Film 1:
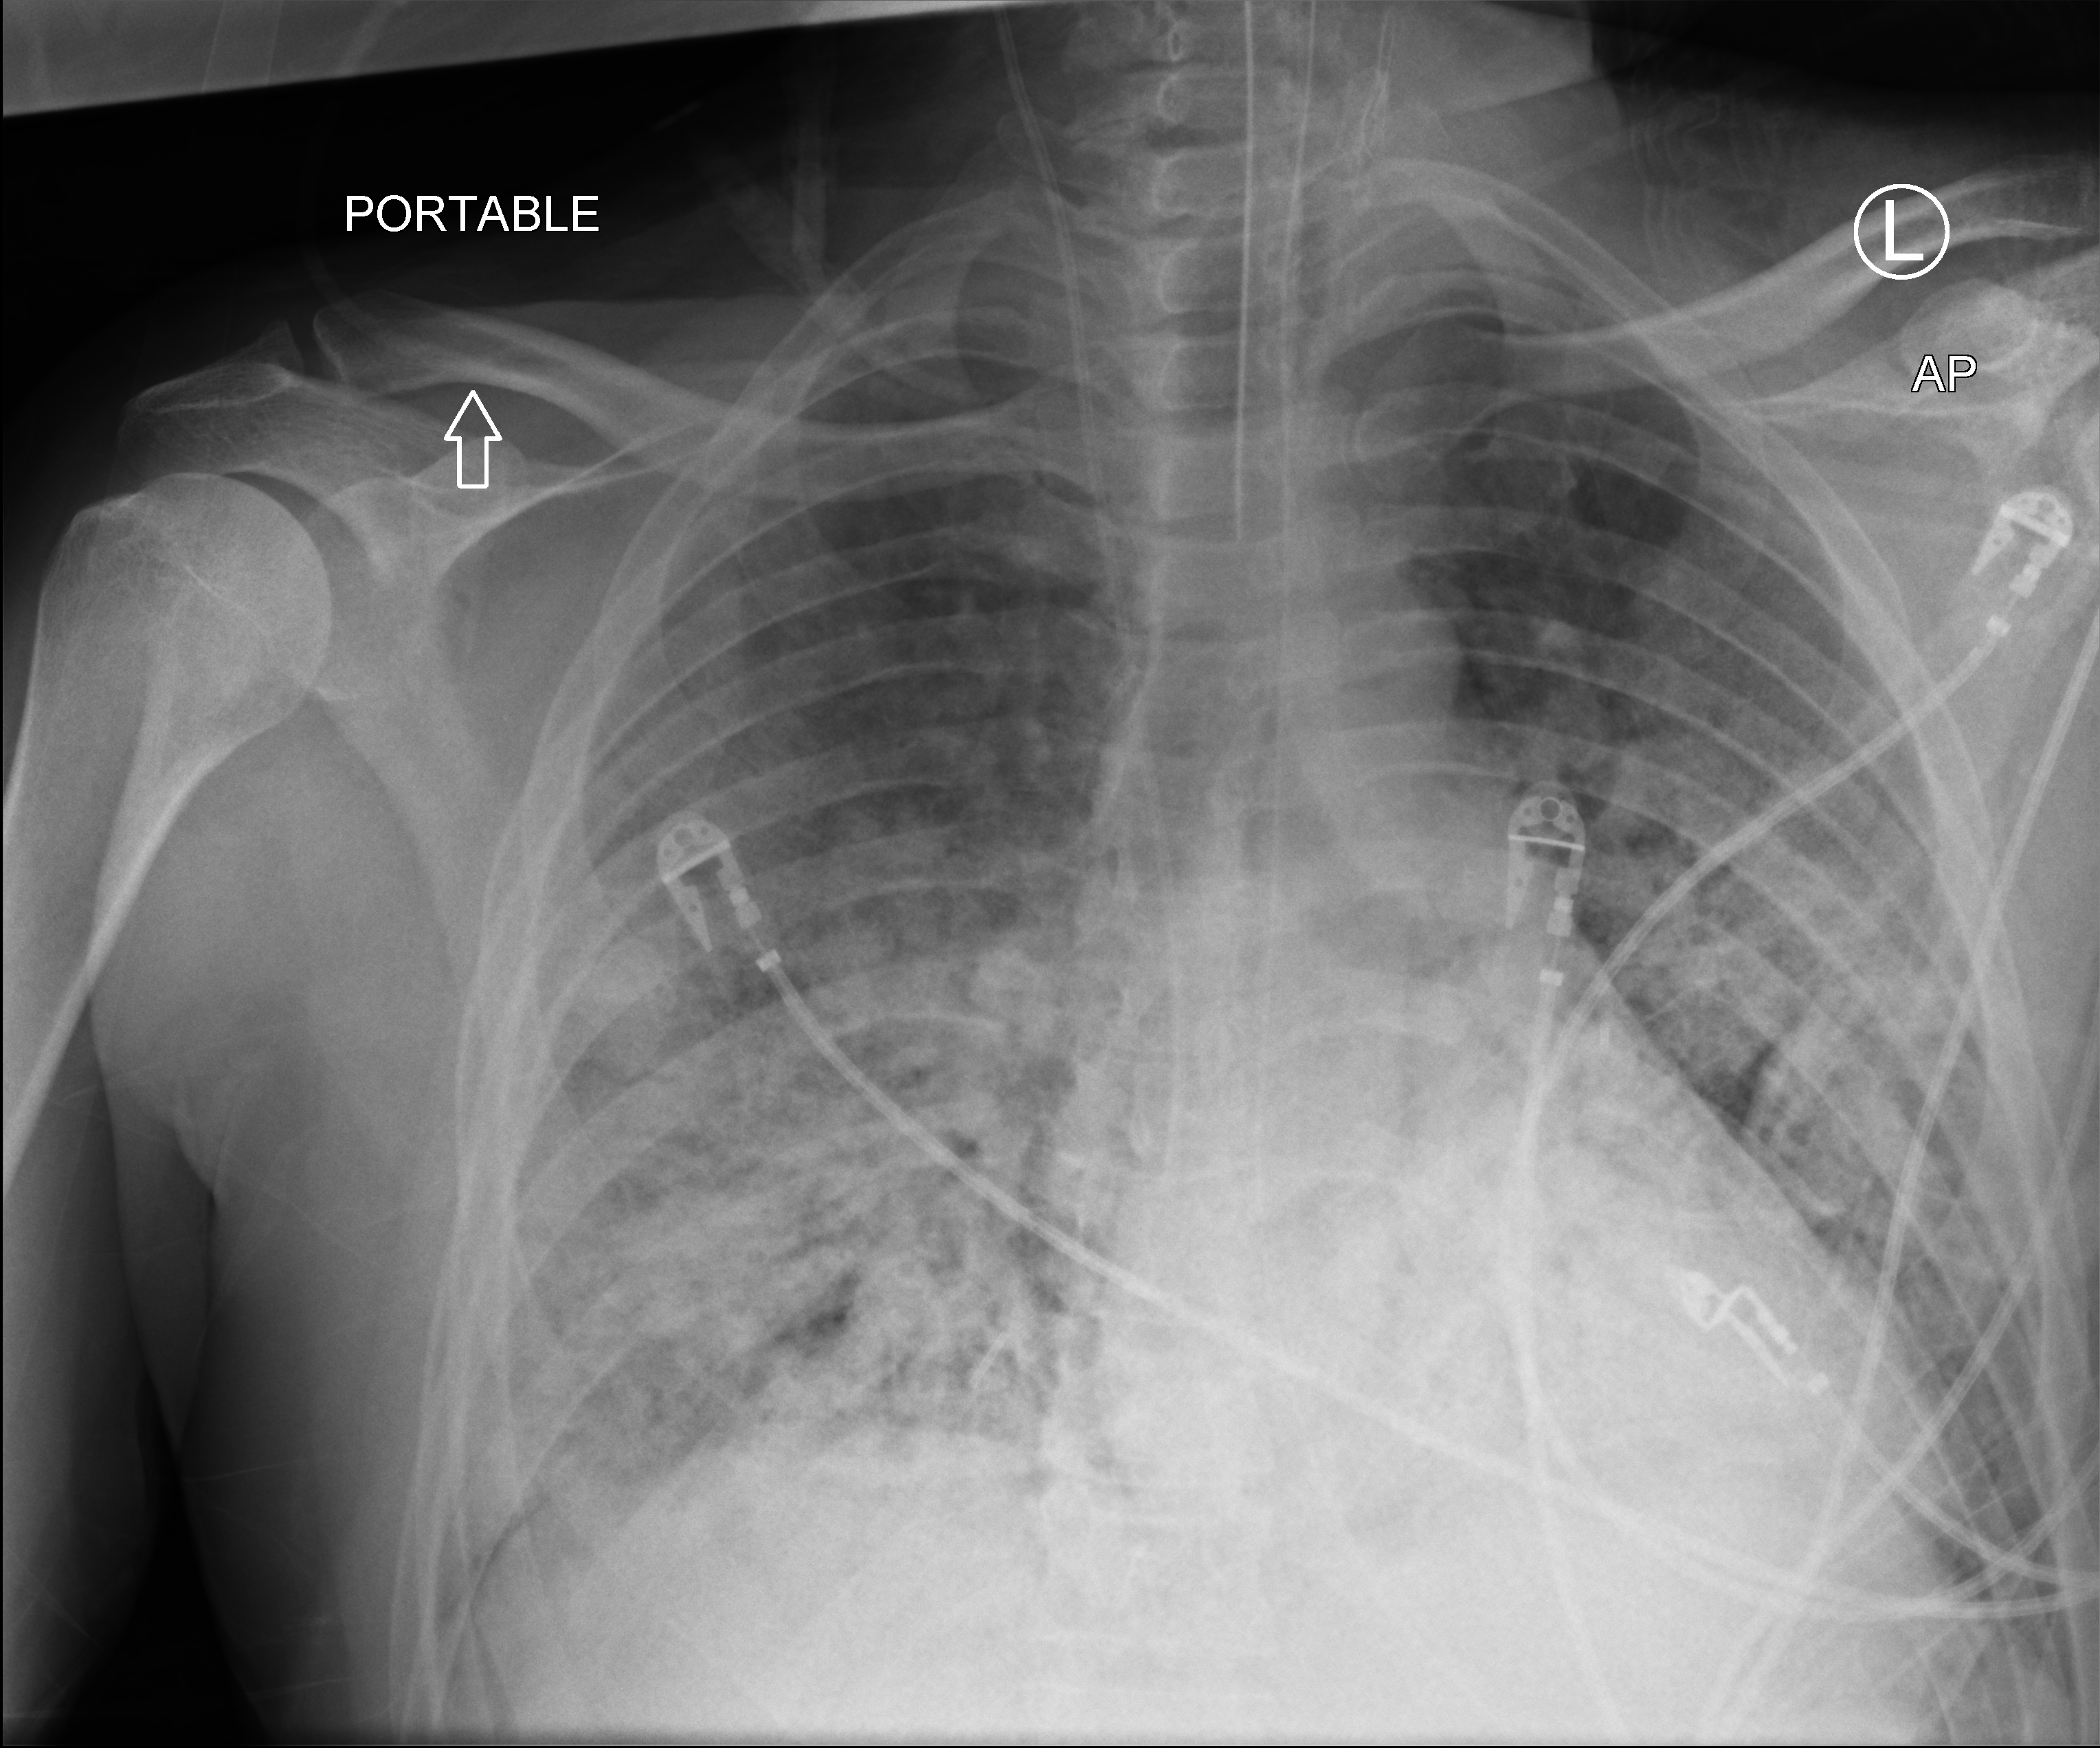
Chest X-ray, frontal view.
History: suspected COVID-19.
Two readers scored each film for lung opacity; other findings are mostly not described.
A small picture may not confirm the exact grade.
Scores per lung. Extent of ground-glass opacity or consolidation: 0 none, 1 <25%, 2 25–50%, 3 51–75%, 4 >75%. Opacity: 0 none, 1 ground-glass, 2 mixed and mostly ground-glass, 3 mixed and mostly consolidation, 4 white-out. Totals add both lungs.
Reader 1: extent right 3, left 3 (total 6); opacity right 3, left 3 (total 6).
Reader 2: extent right 3, left 3 (total 6); opacity right 3, left 3 (total 6).
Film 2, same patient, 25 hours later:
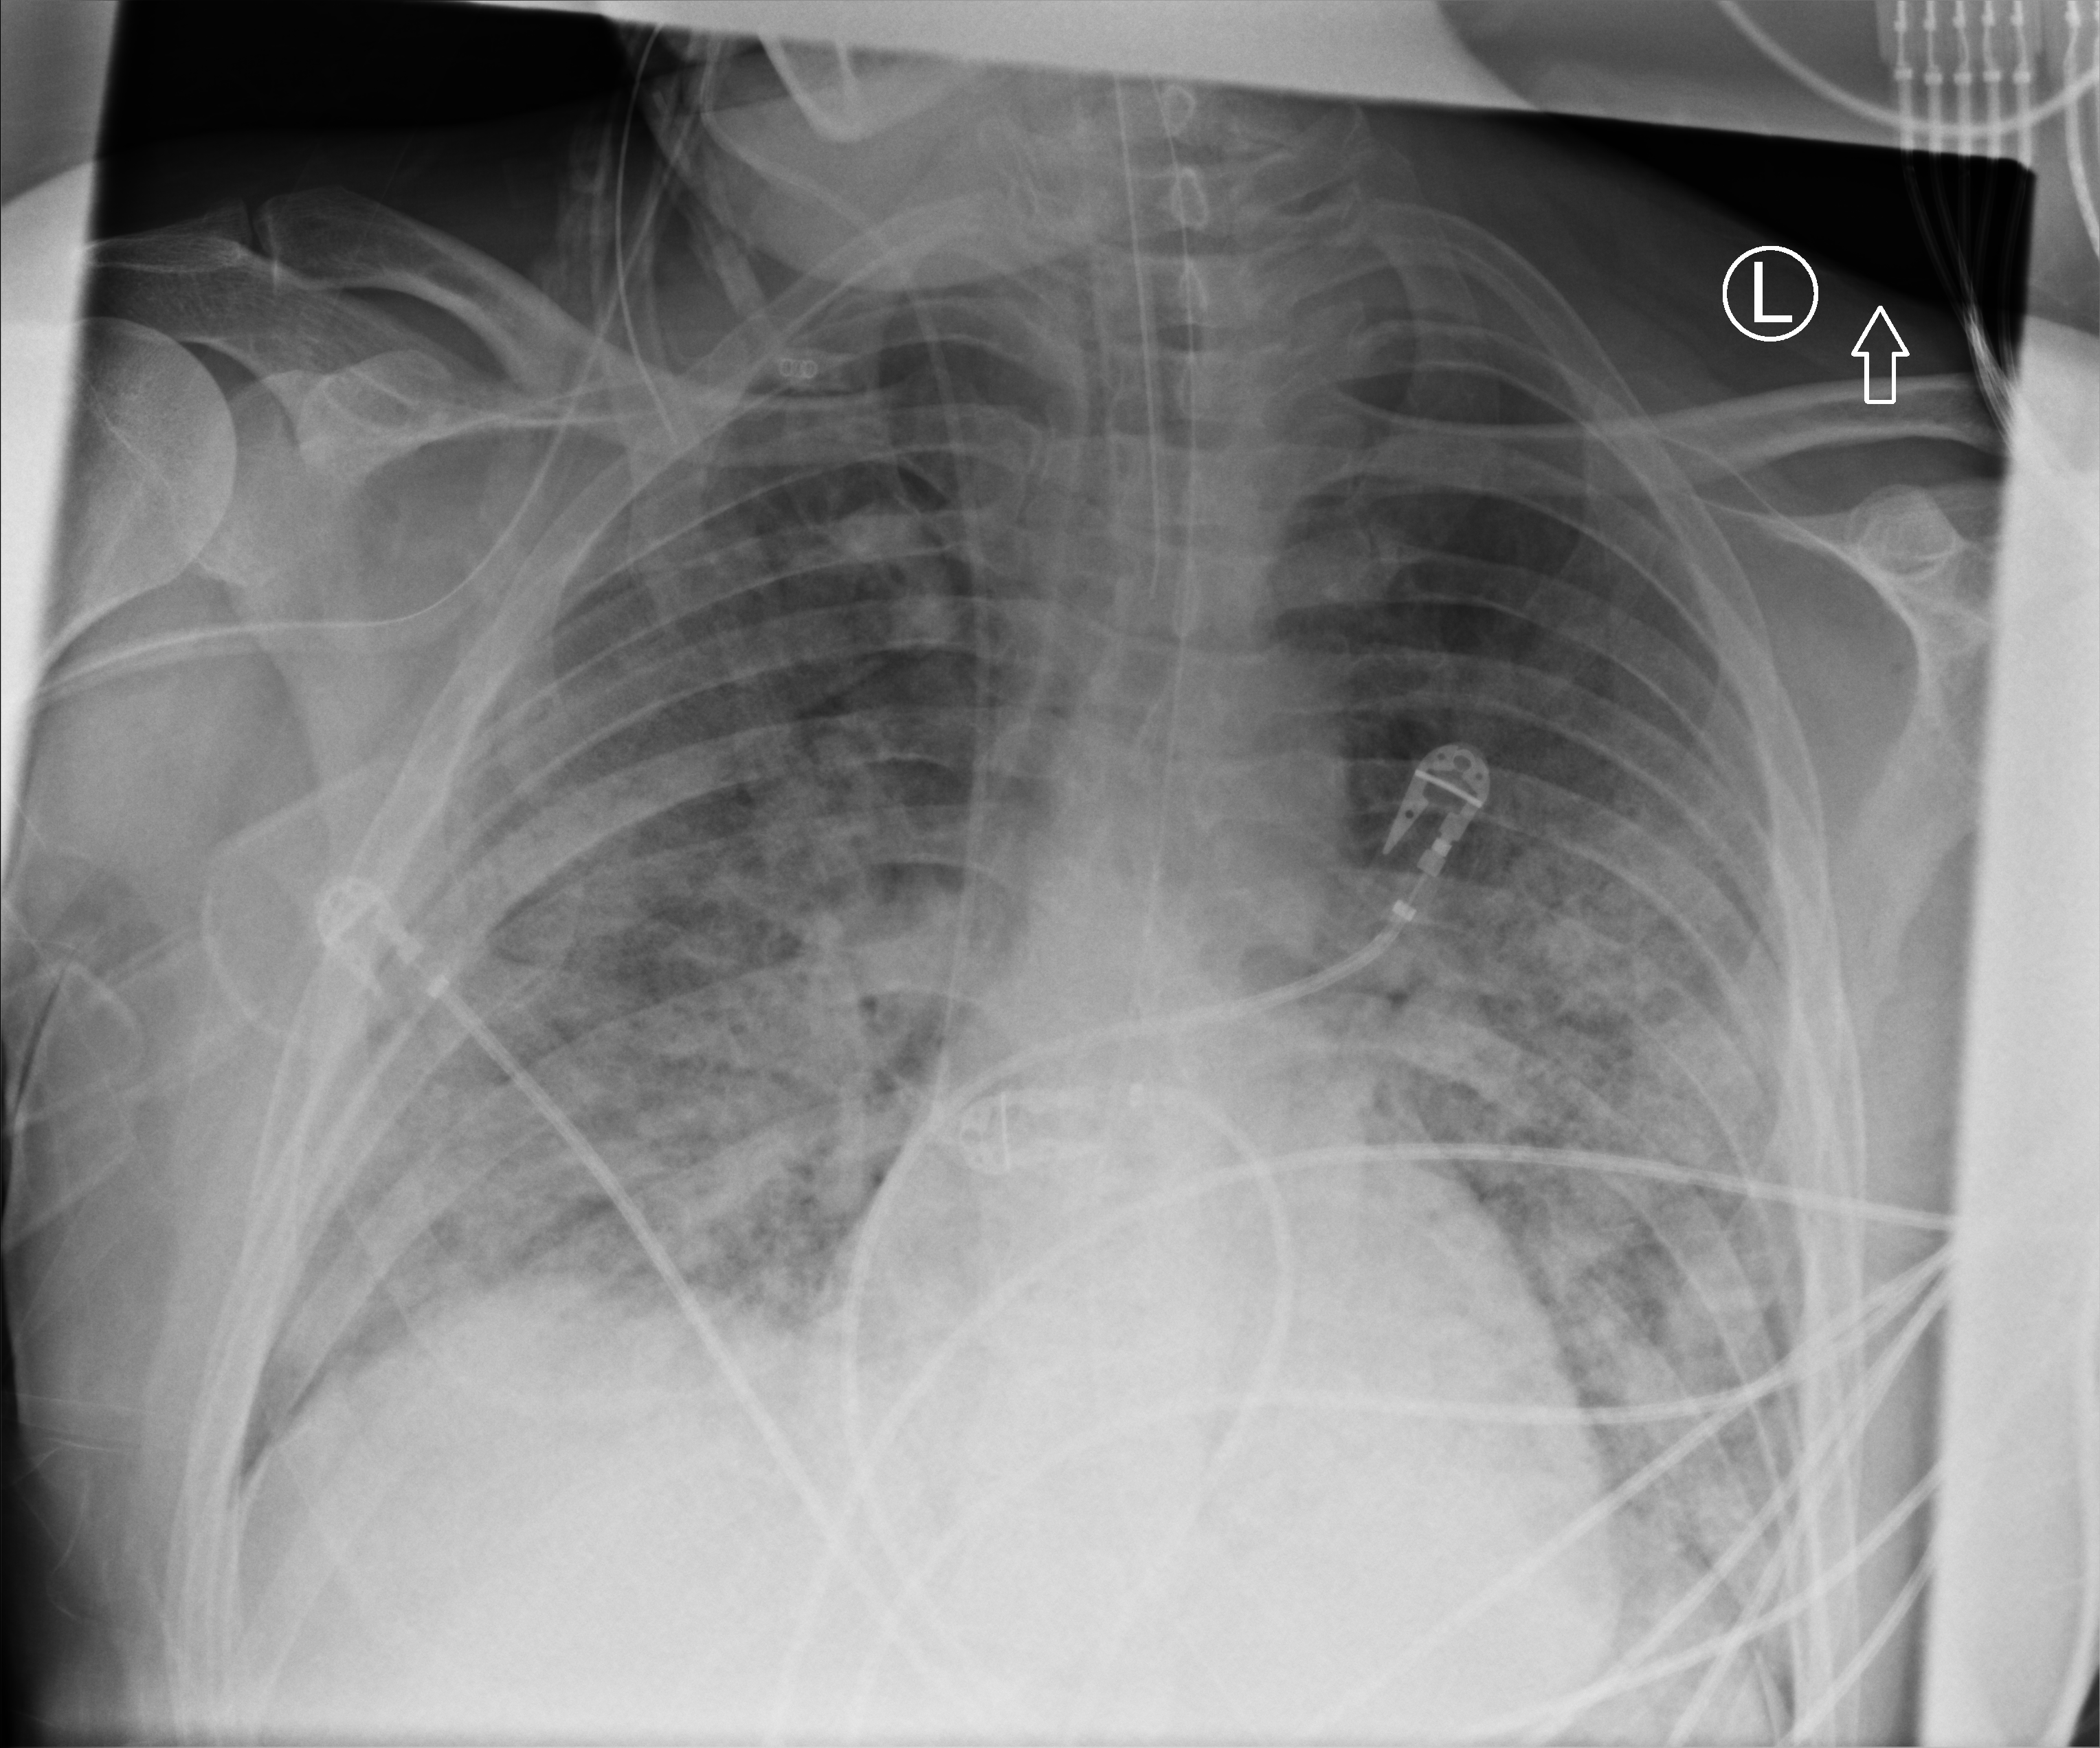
Reader 1: extent right 4, left 3 (total 7); opacity right 3, left 3 (total 6).
Reader 2: extent right 3, left 3 (total 6); opacity right 3, left 3 (total 6).
Mean total extent rose from 6 of 8 on the first film to 6.5 on the last.